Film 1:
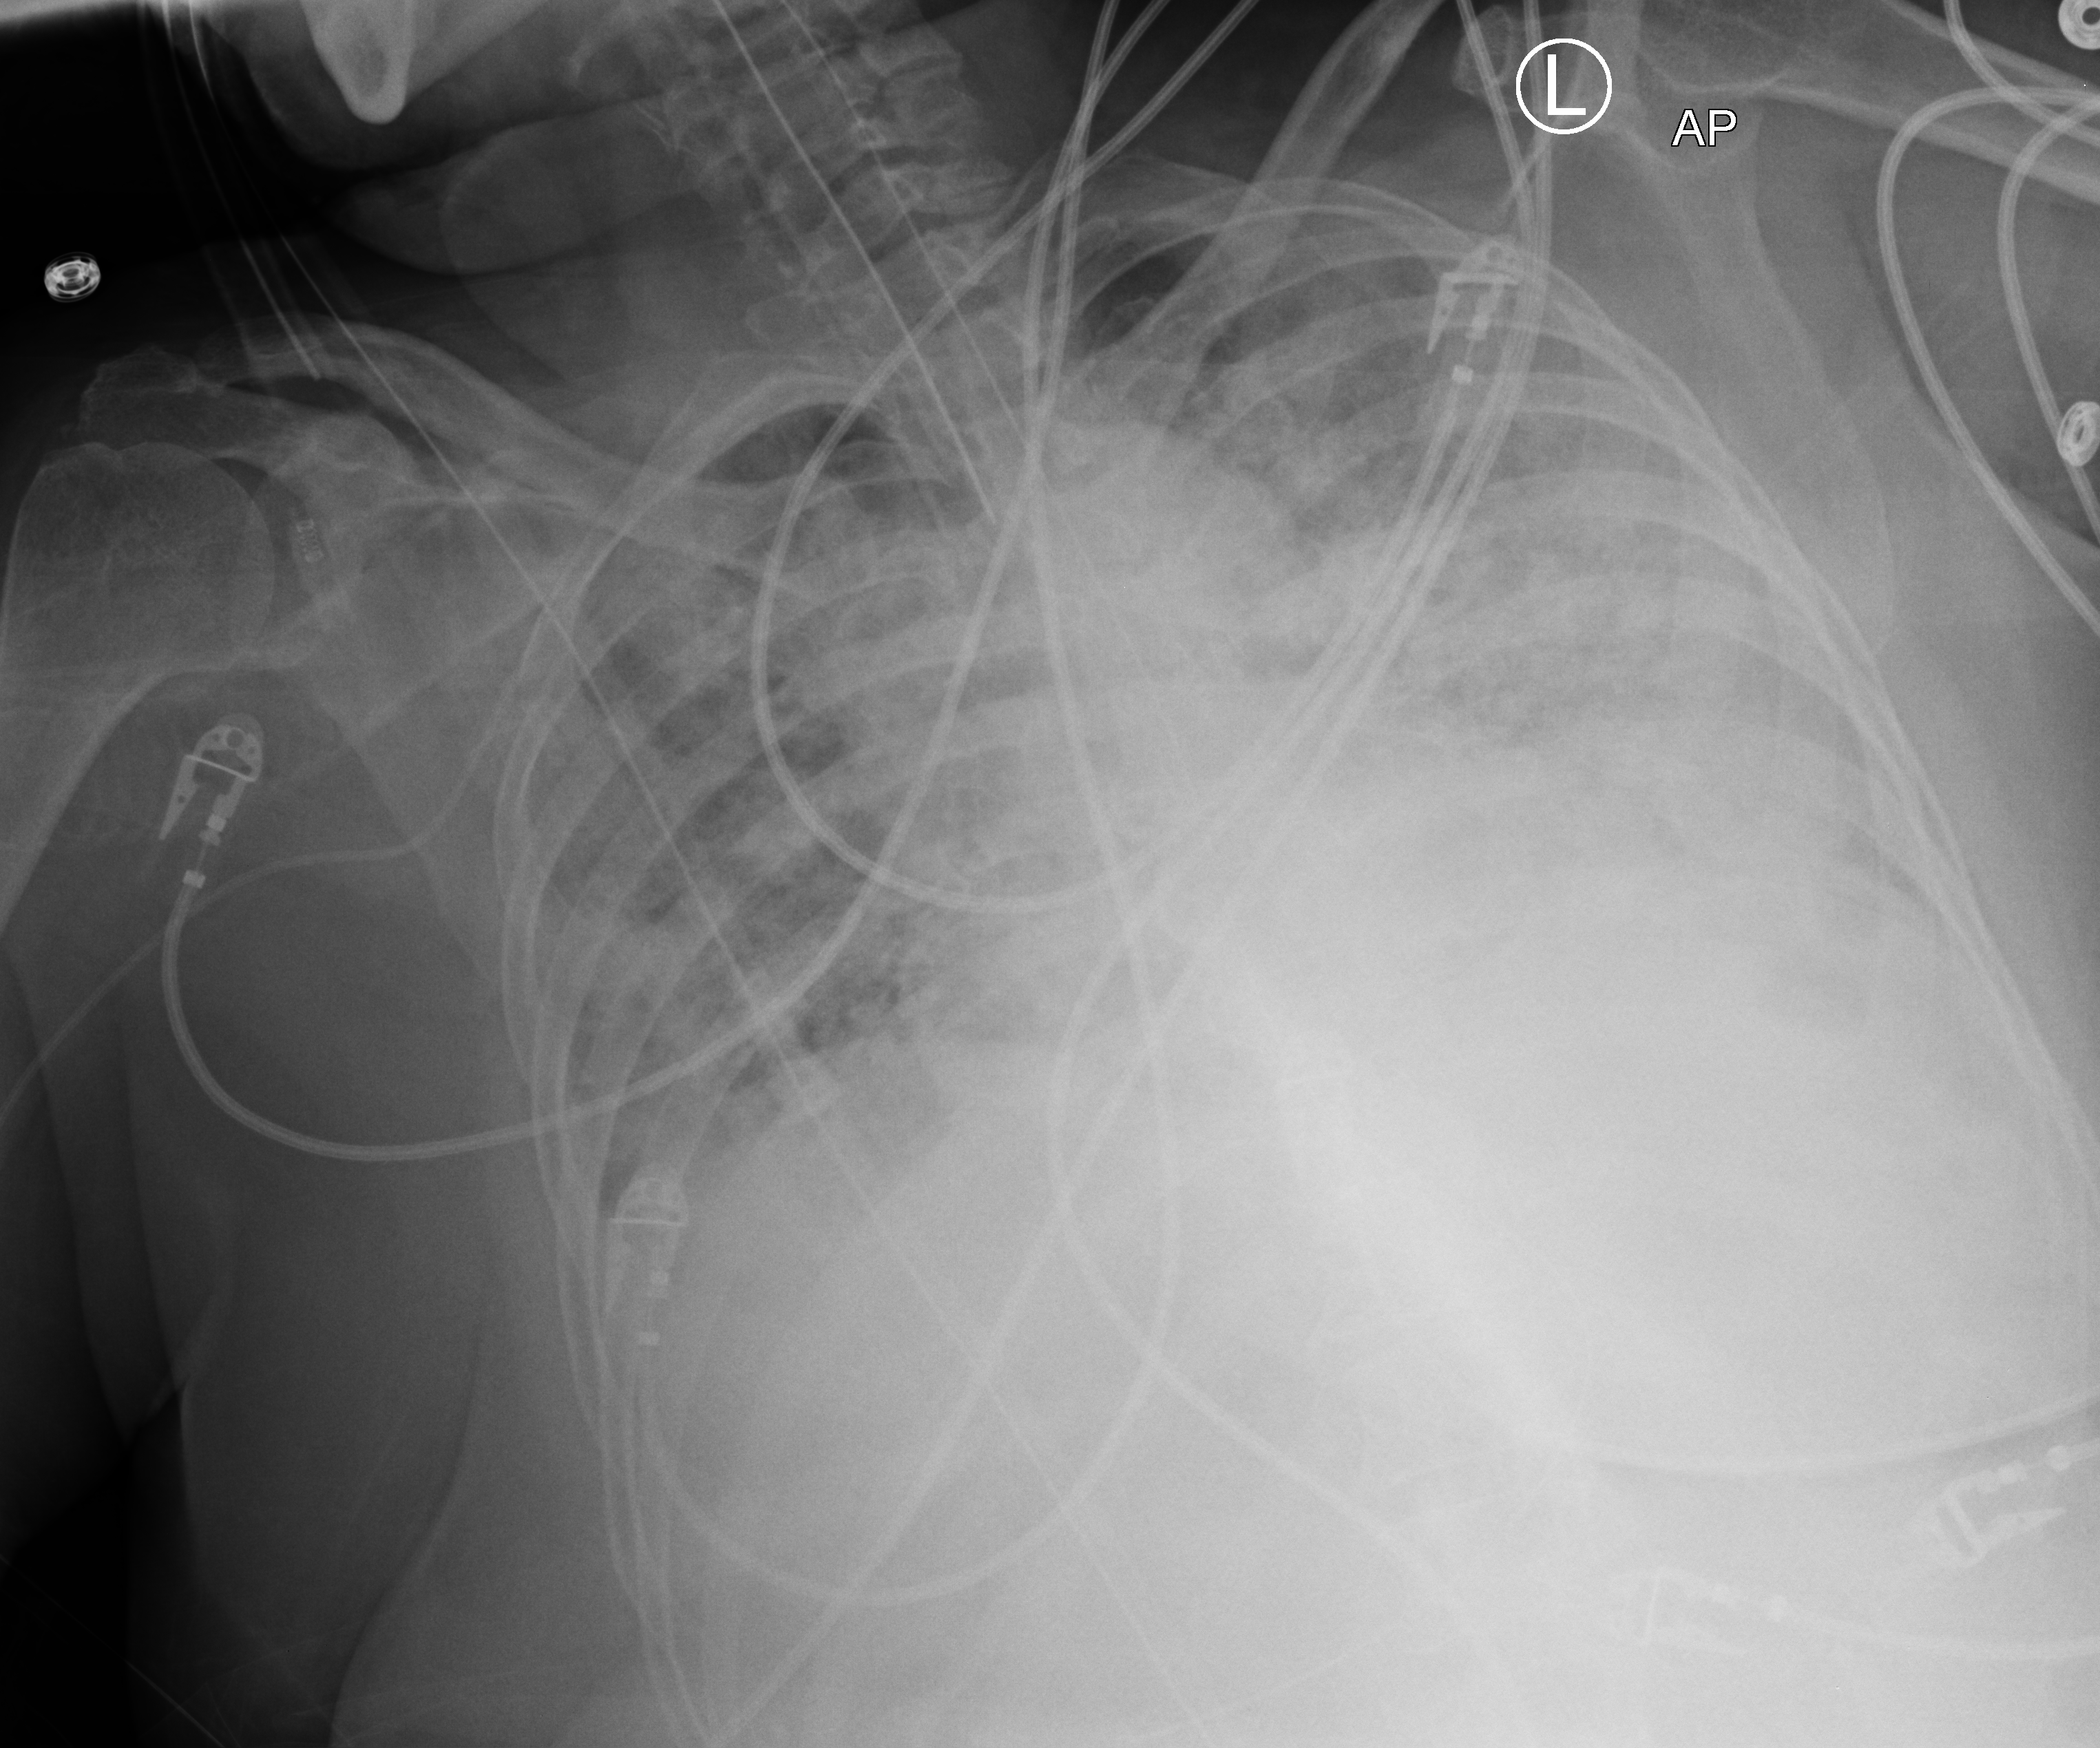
Frontal chest film.
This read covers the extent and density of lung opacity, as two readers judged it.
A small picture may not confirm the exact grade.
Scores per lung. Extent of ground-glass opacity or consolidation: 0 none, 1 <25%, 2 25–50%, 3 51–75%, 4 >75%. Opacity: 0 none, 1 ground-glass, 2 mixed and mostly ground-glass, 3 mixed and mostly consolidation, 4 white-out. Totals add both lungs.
{"reads": [{"right_extent": 4, "right_opacity": 3, "left_extent": 4, "left_opacity": 3}, {"right_extent": 3, "right_opacity": 3, "left_extent": 3, "left_opacity": 4}]}
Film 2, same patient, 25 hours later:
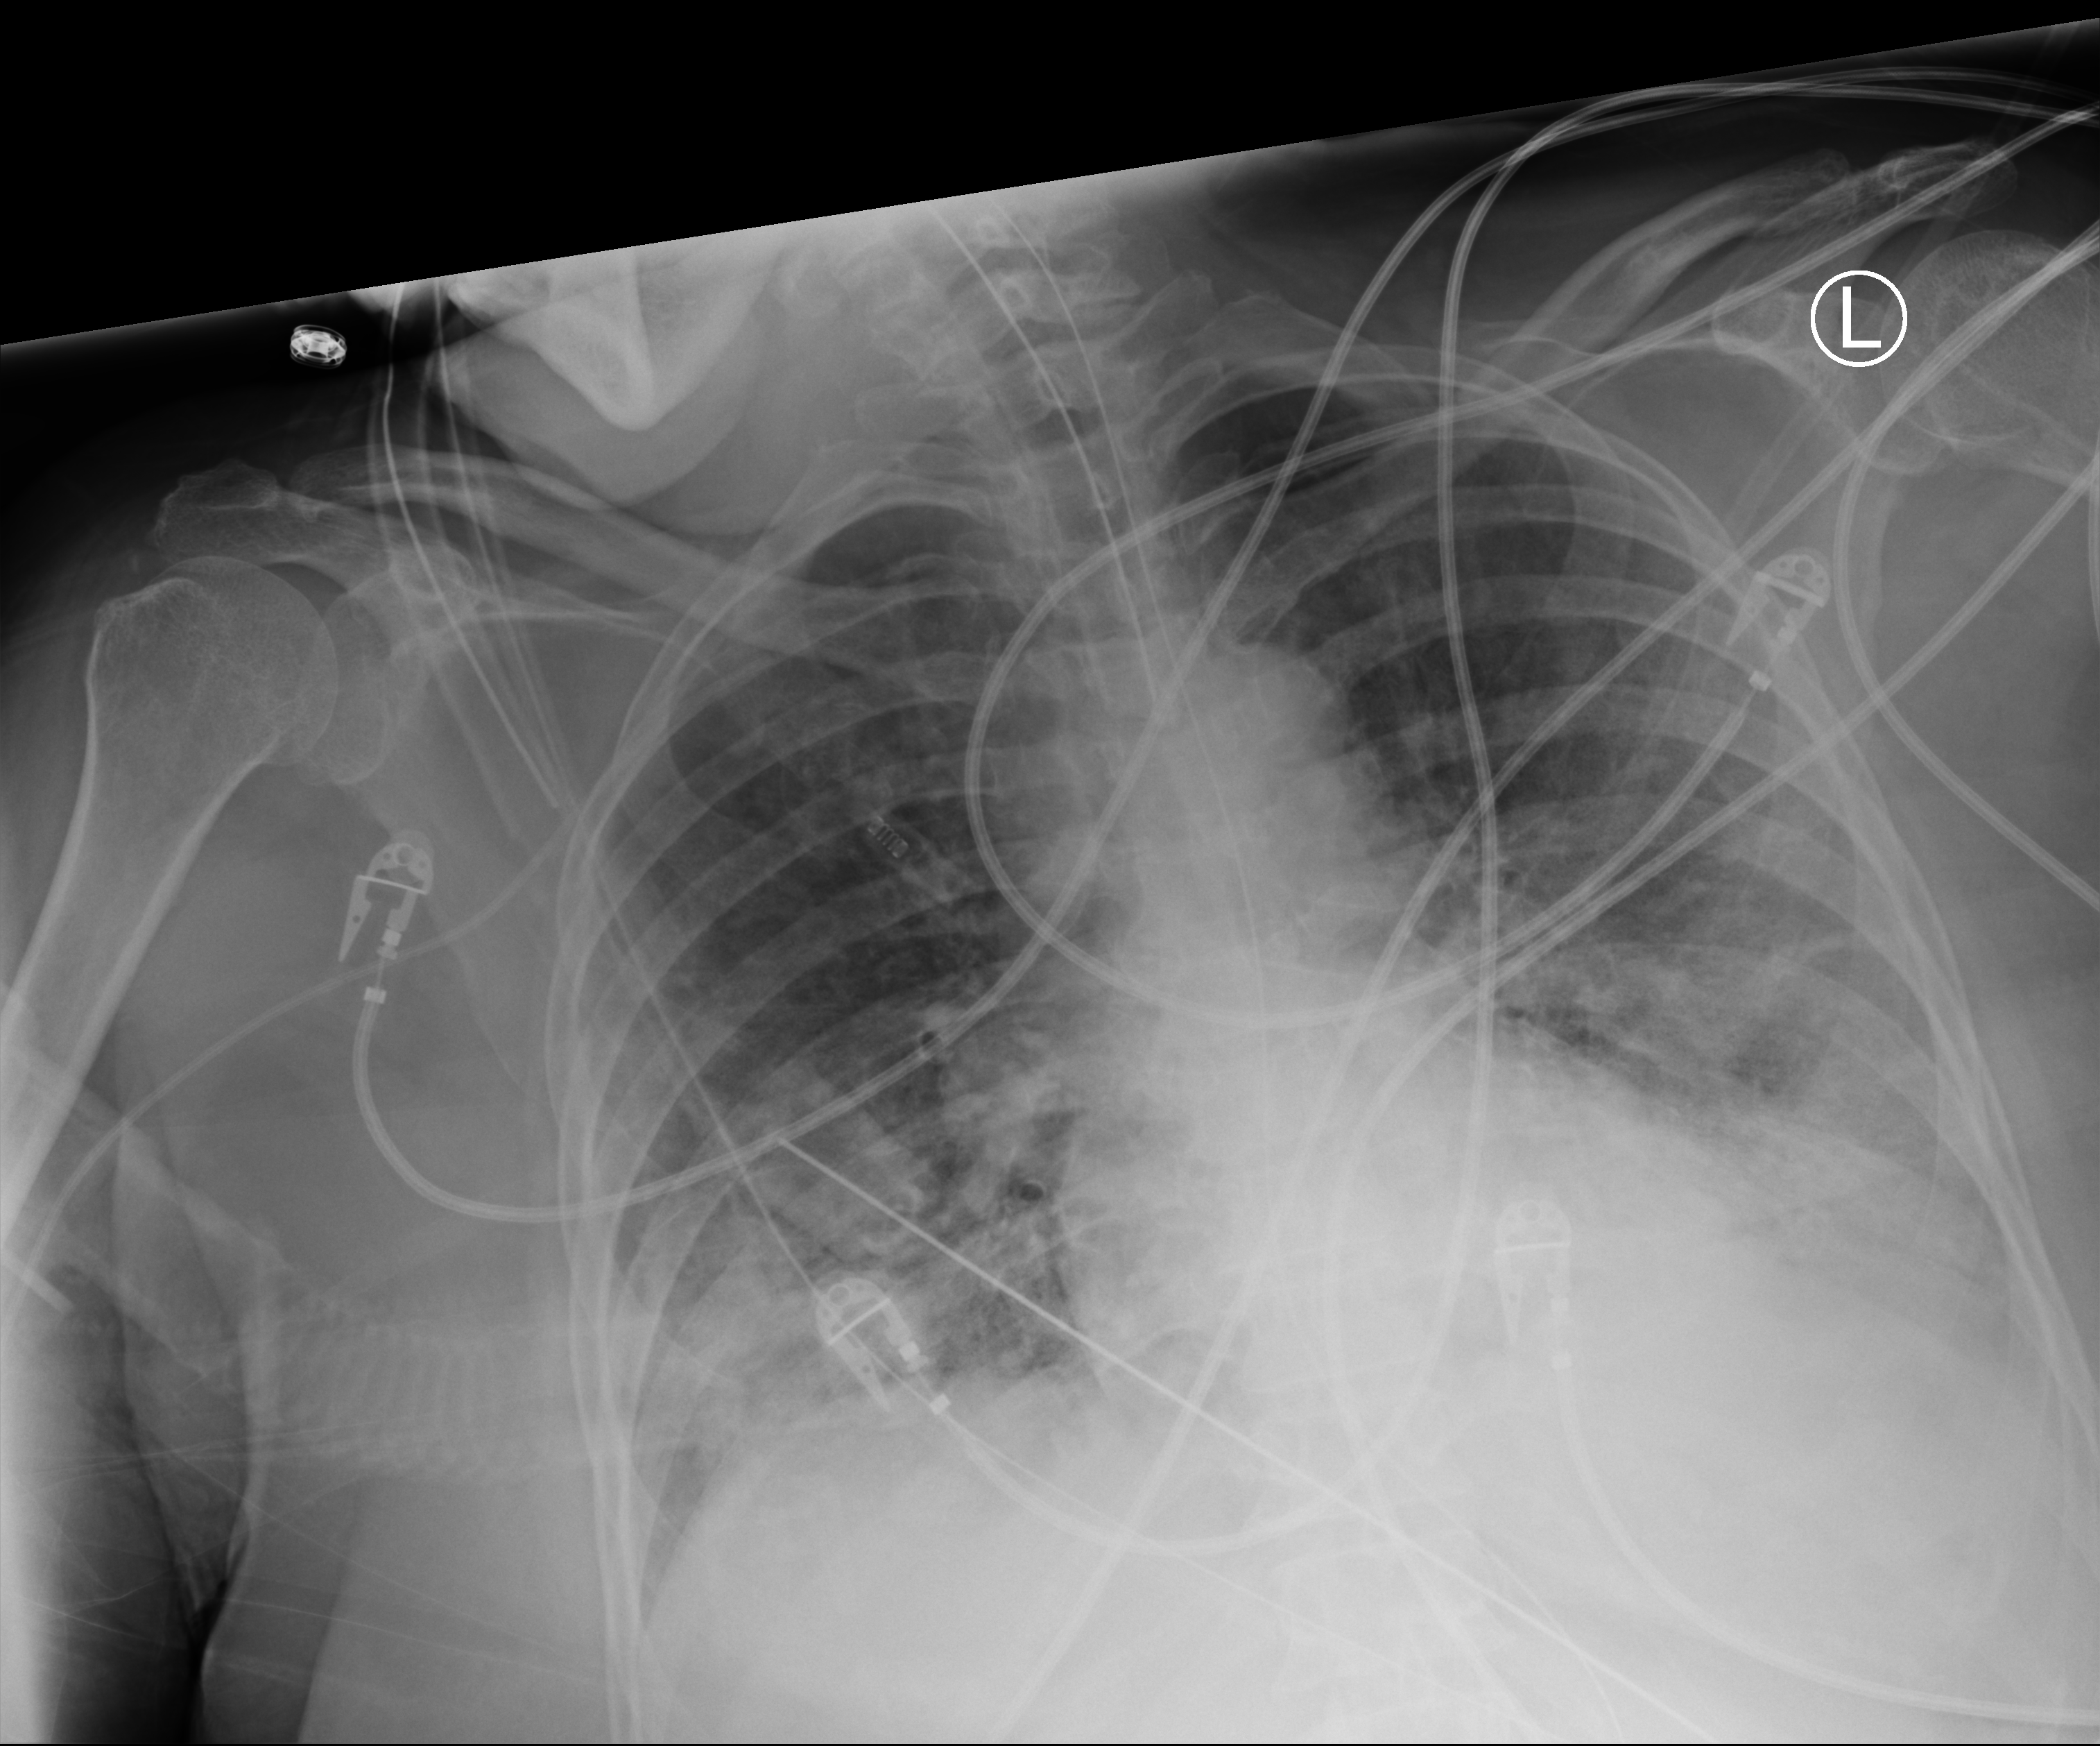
{"reads": [{"right_extent": 3, "right_opacity": 3, "left_extent": 3, "left_opacity": 3}, {"right_extent": 3, "right_opacity": 2, "left_extent": 3, "left_opacity": 2}]}
From the first film to the last, mean total extent fell from 7 to 6 of 8.